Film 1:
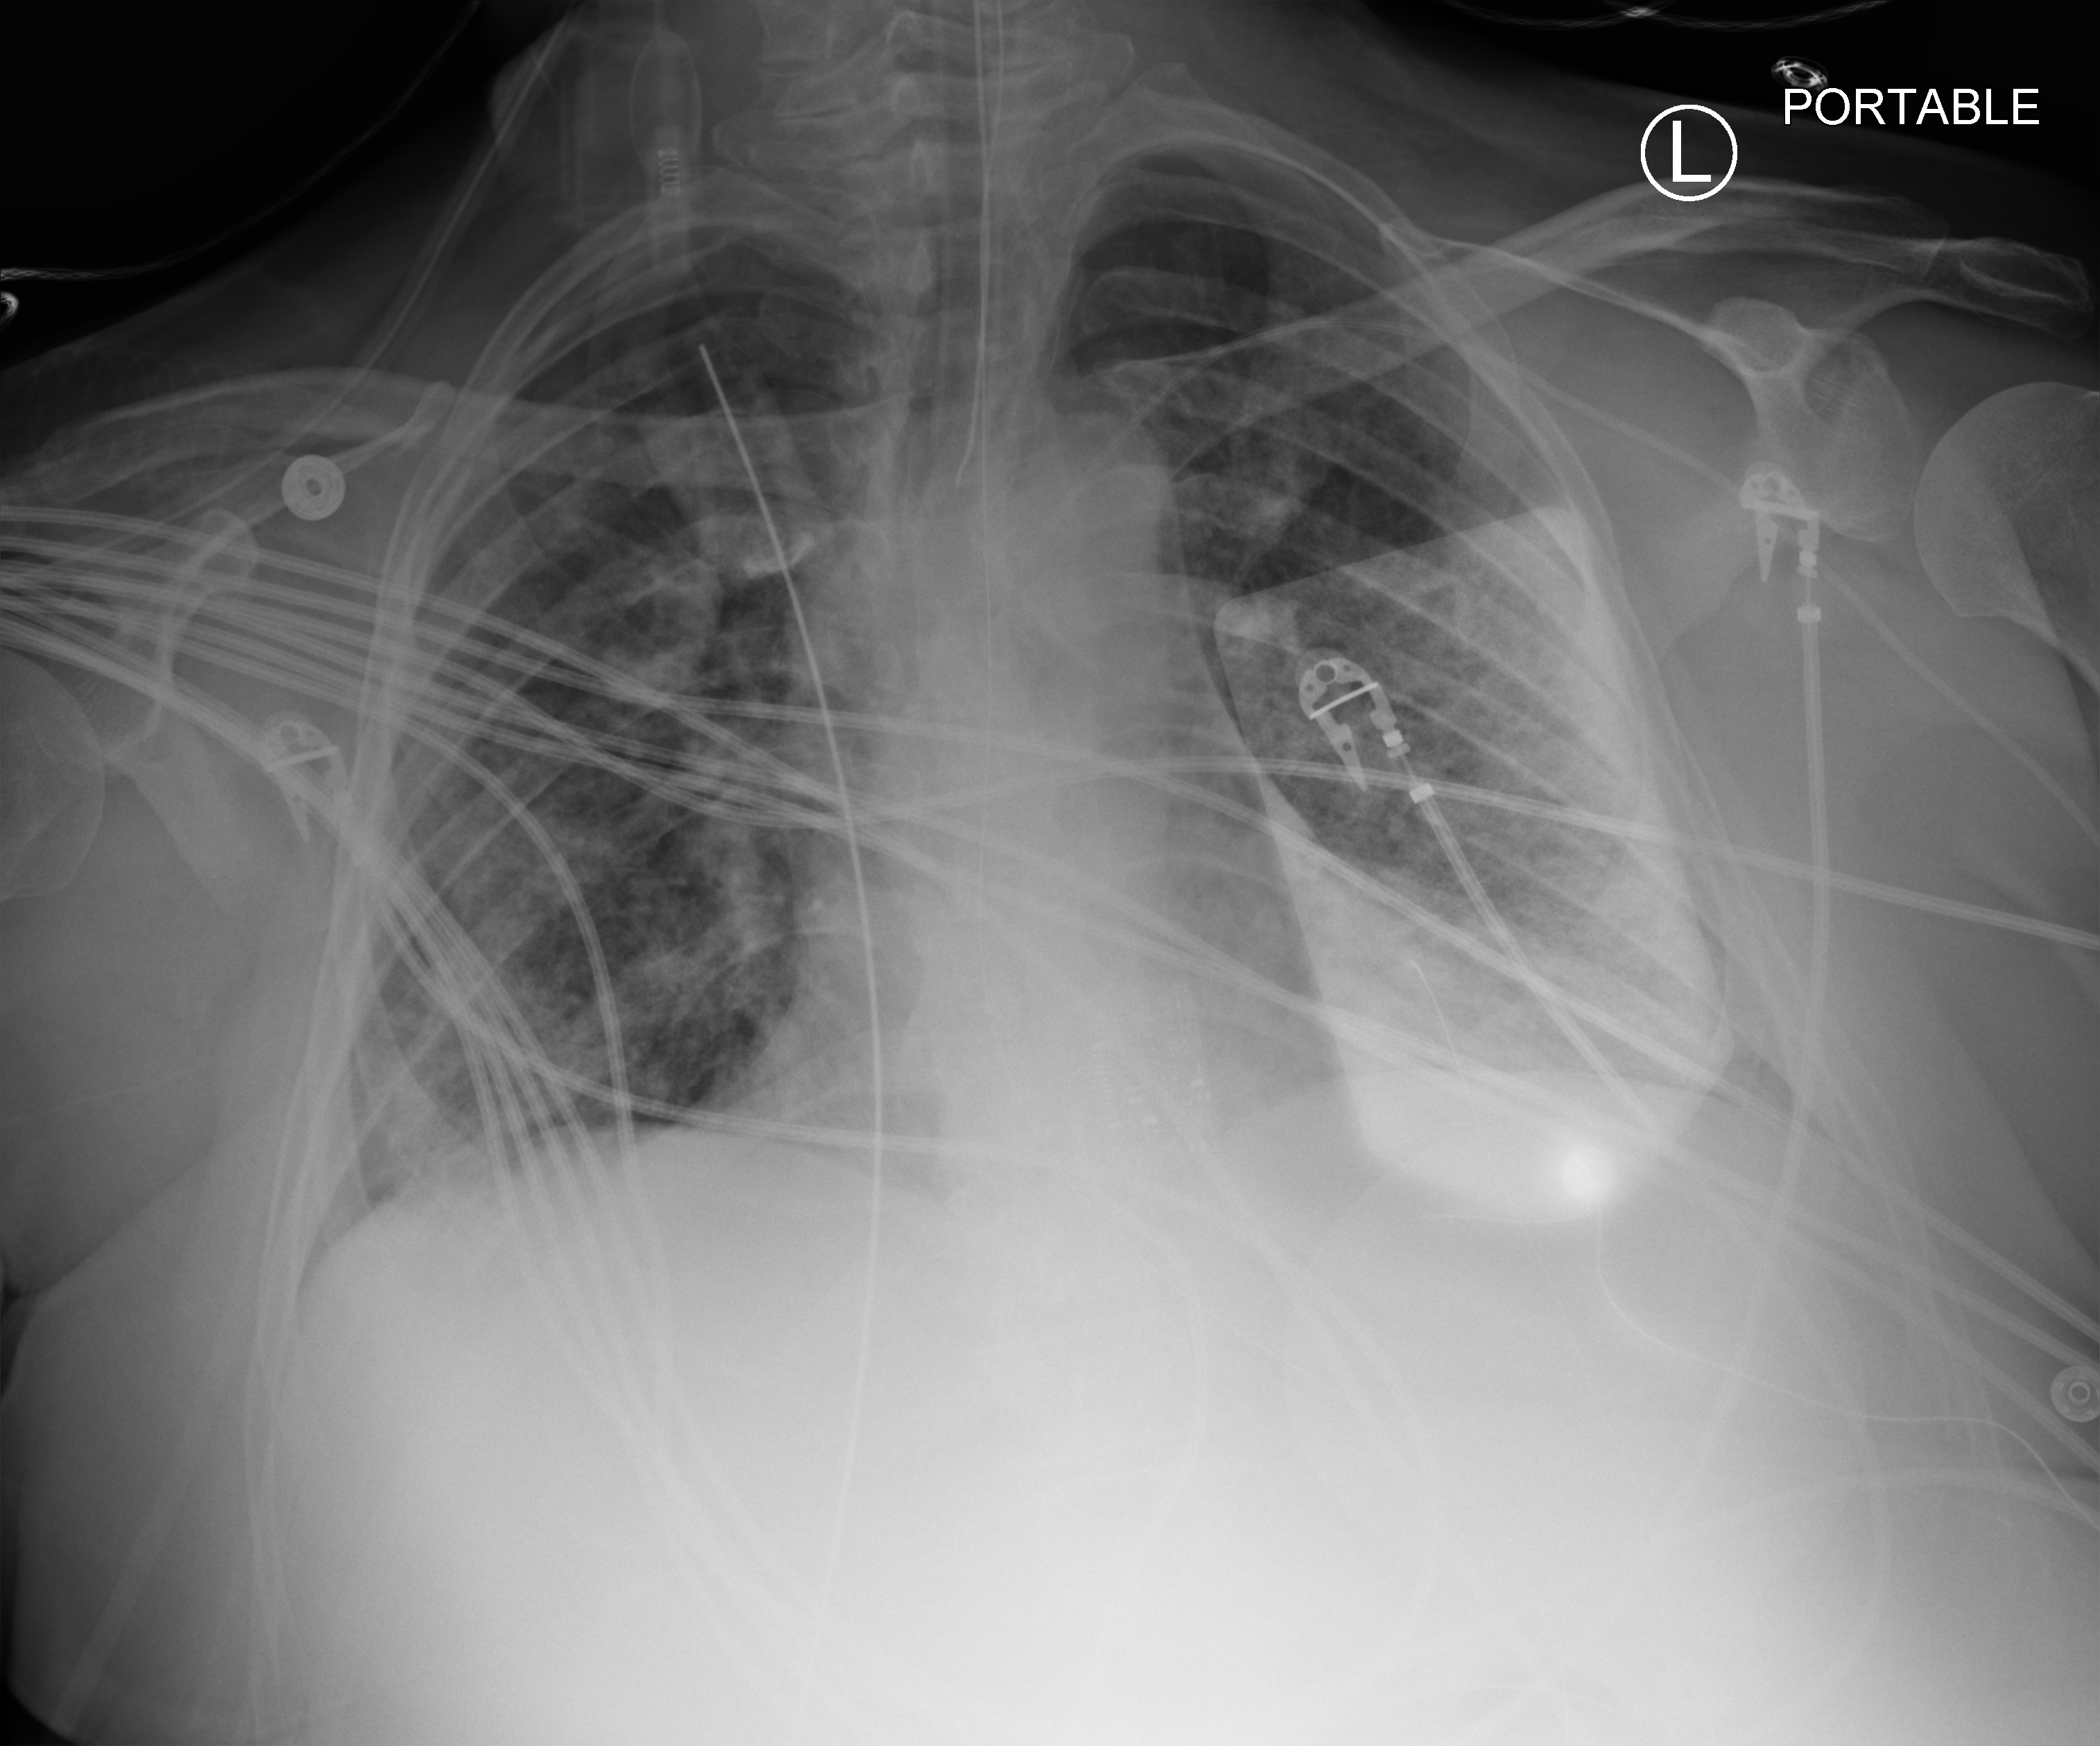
Frontal chest radiograph.
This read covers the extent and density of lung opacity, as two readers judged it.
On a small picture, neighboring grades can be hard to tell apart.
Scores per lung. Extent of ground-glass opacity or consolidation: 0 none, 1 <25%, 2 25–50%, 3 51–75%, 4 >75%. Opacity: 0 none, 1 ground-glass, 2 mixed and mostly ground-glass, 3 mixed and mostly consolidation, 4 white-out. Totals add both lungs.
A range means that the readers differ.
Right lung extent 3, opacity 1; left lung extent 3, opacity 1. Mean totals: extent 6 of 8, opacity 2 of 8.
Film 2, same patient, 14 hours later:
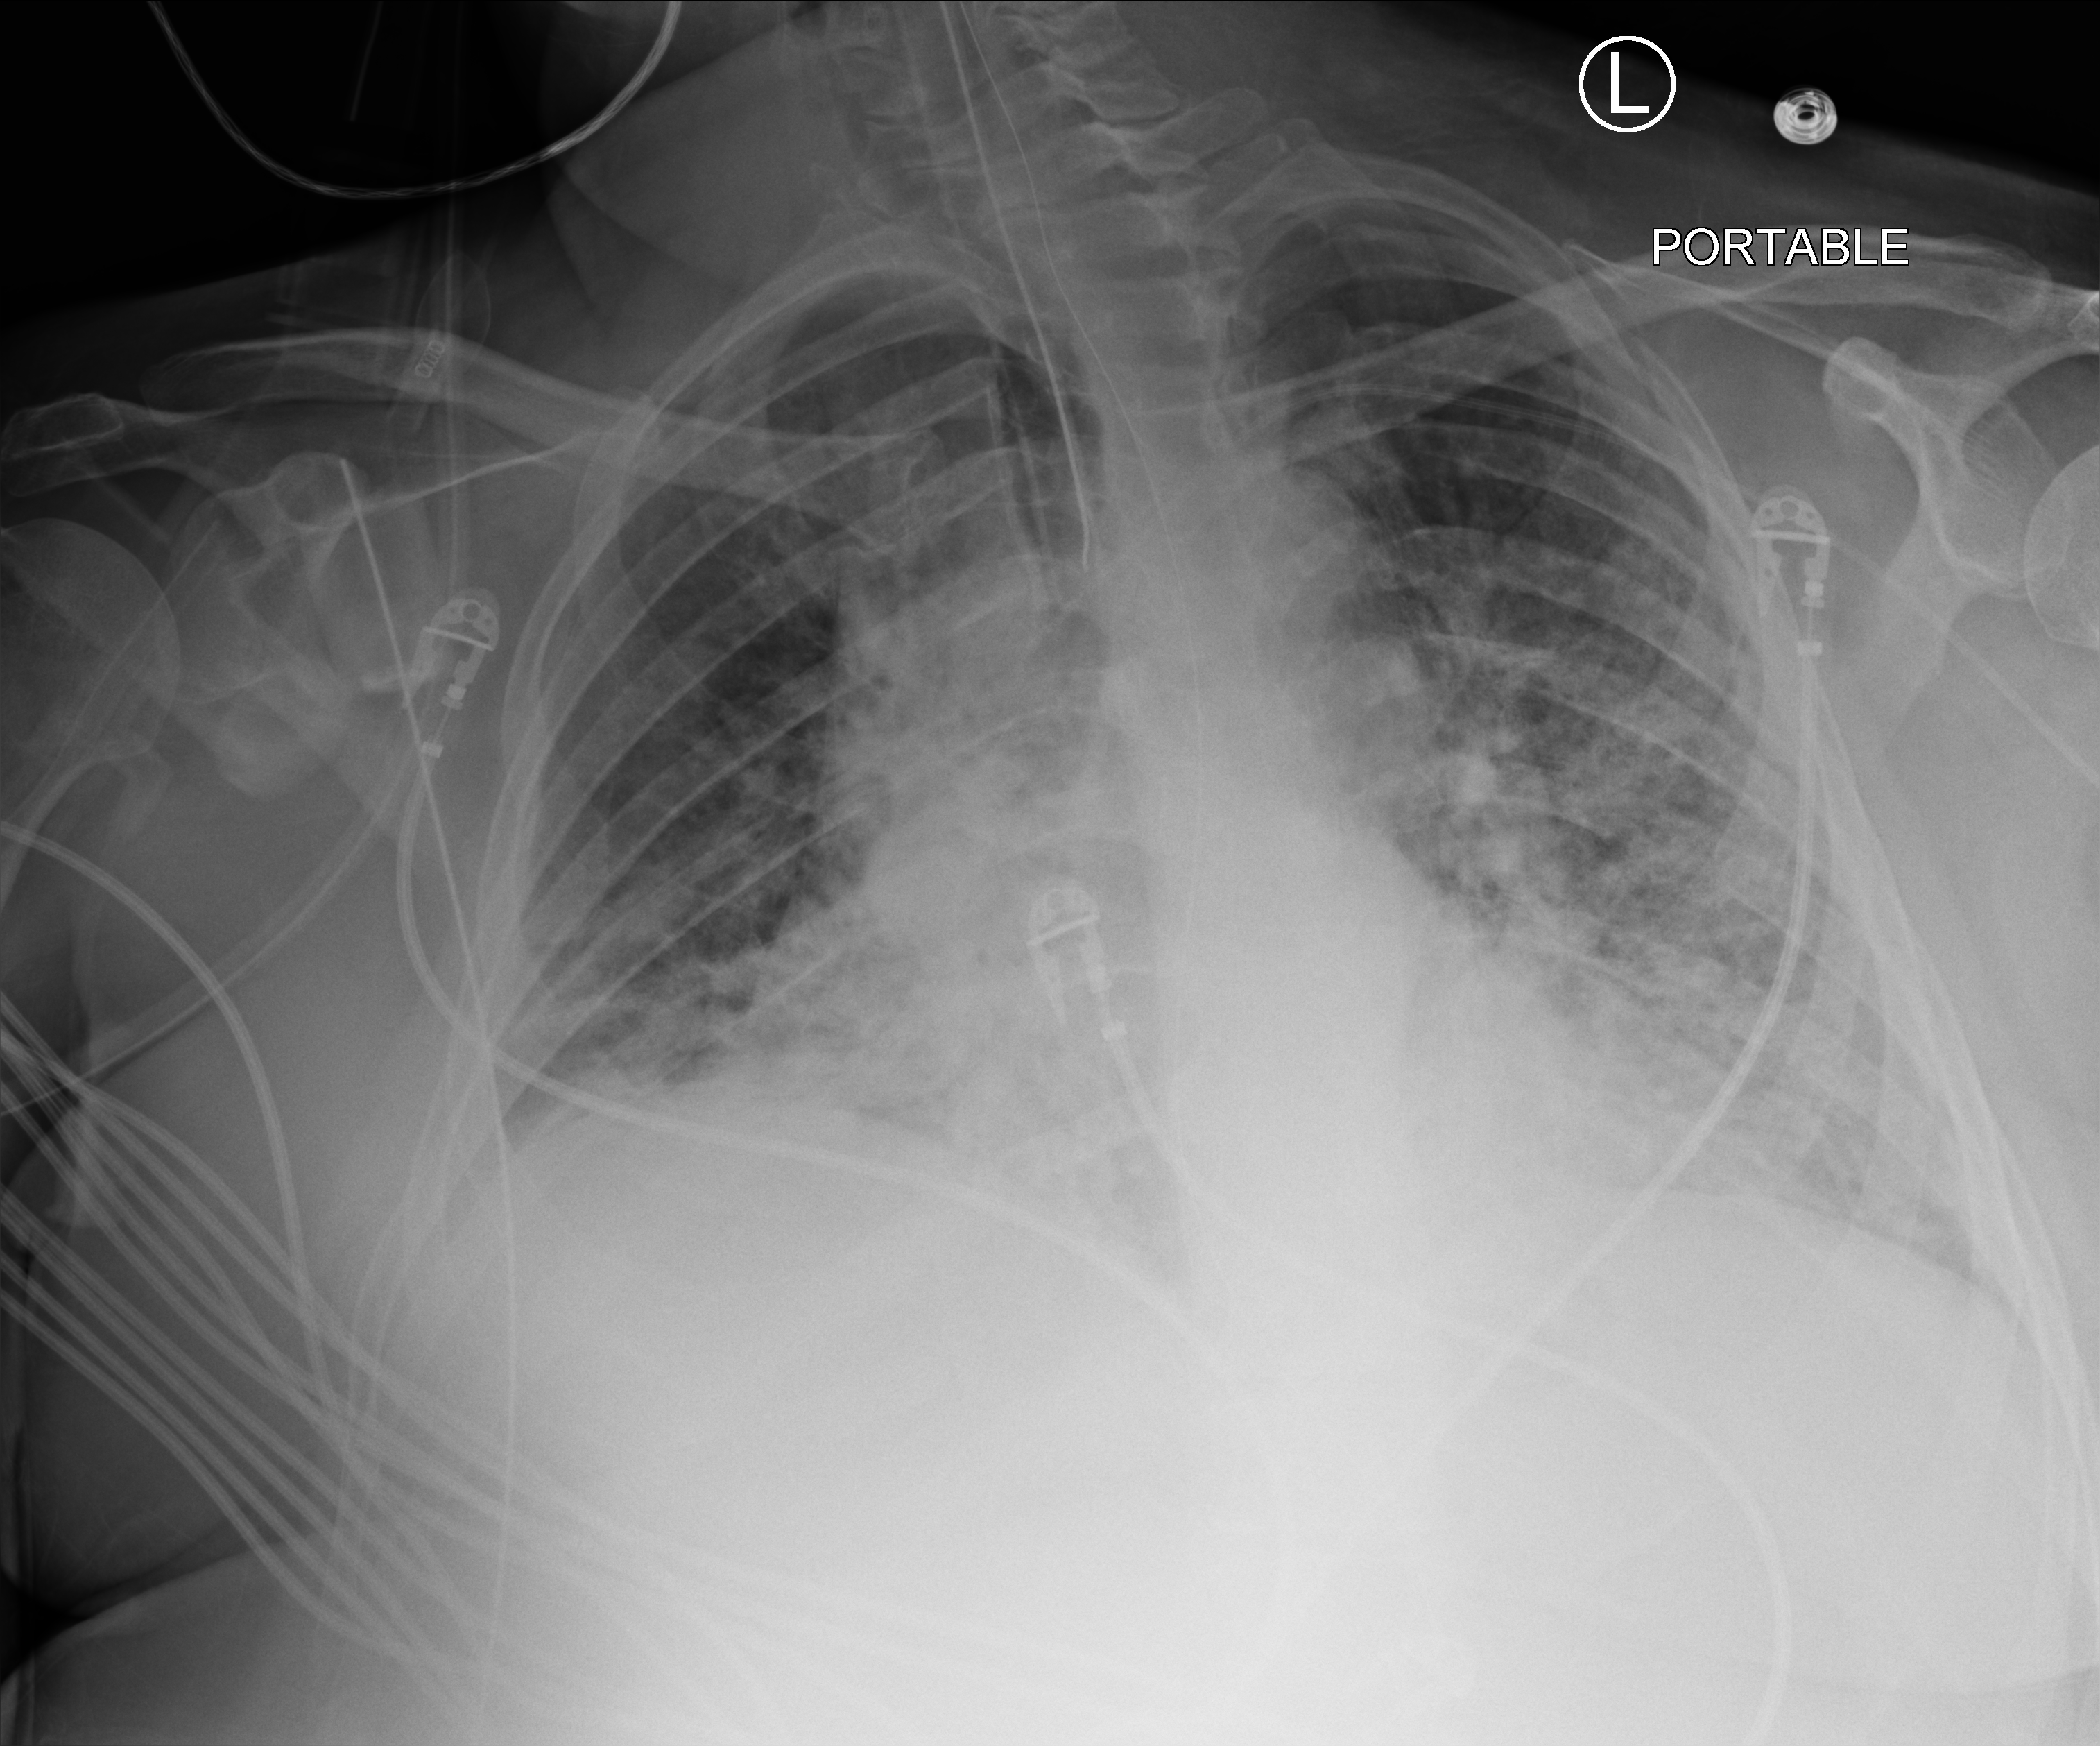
Right lung extent 2, opacity 1–2; left lung extent 3, opacity 1–2. Mean totals: extent 5 of 8, opacity 3 of 8.
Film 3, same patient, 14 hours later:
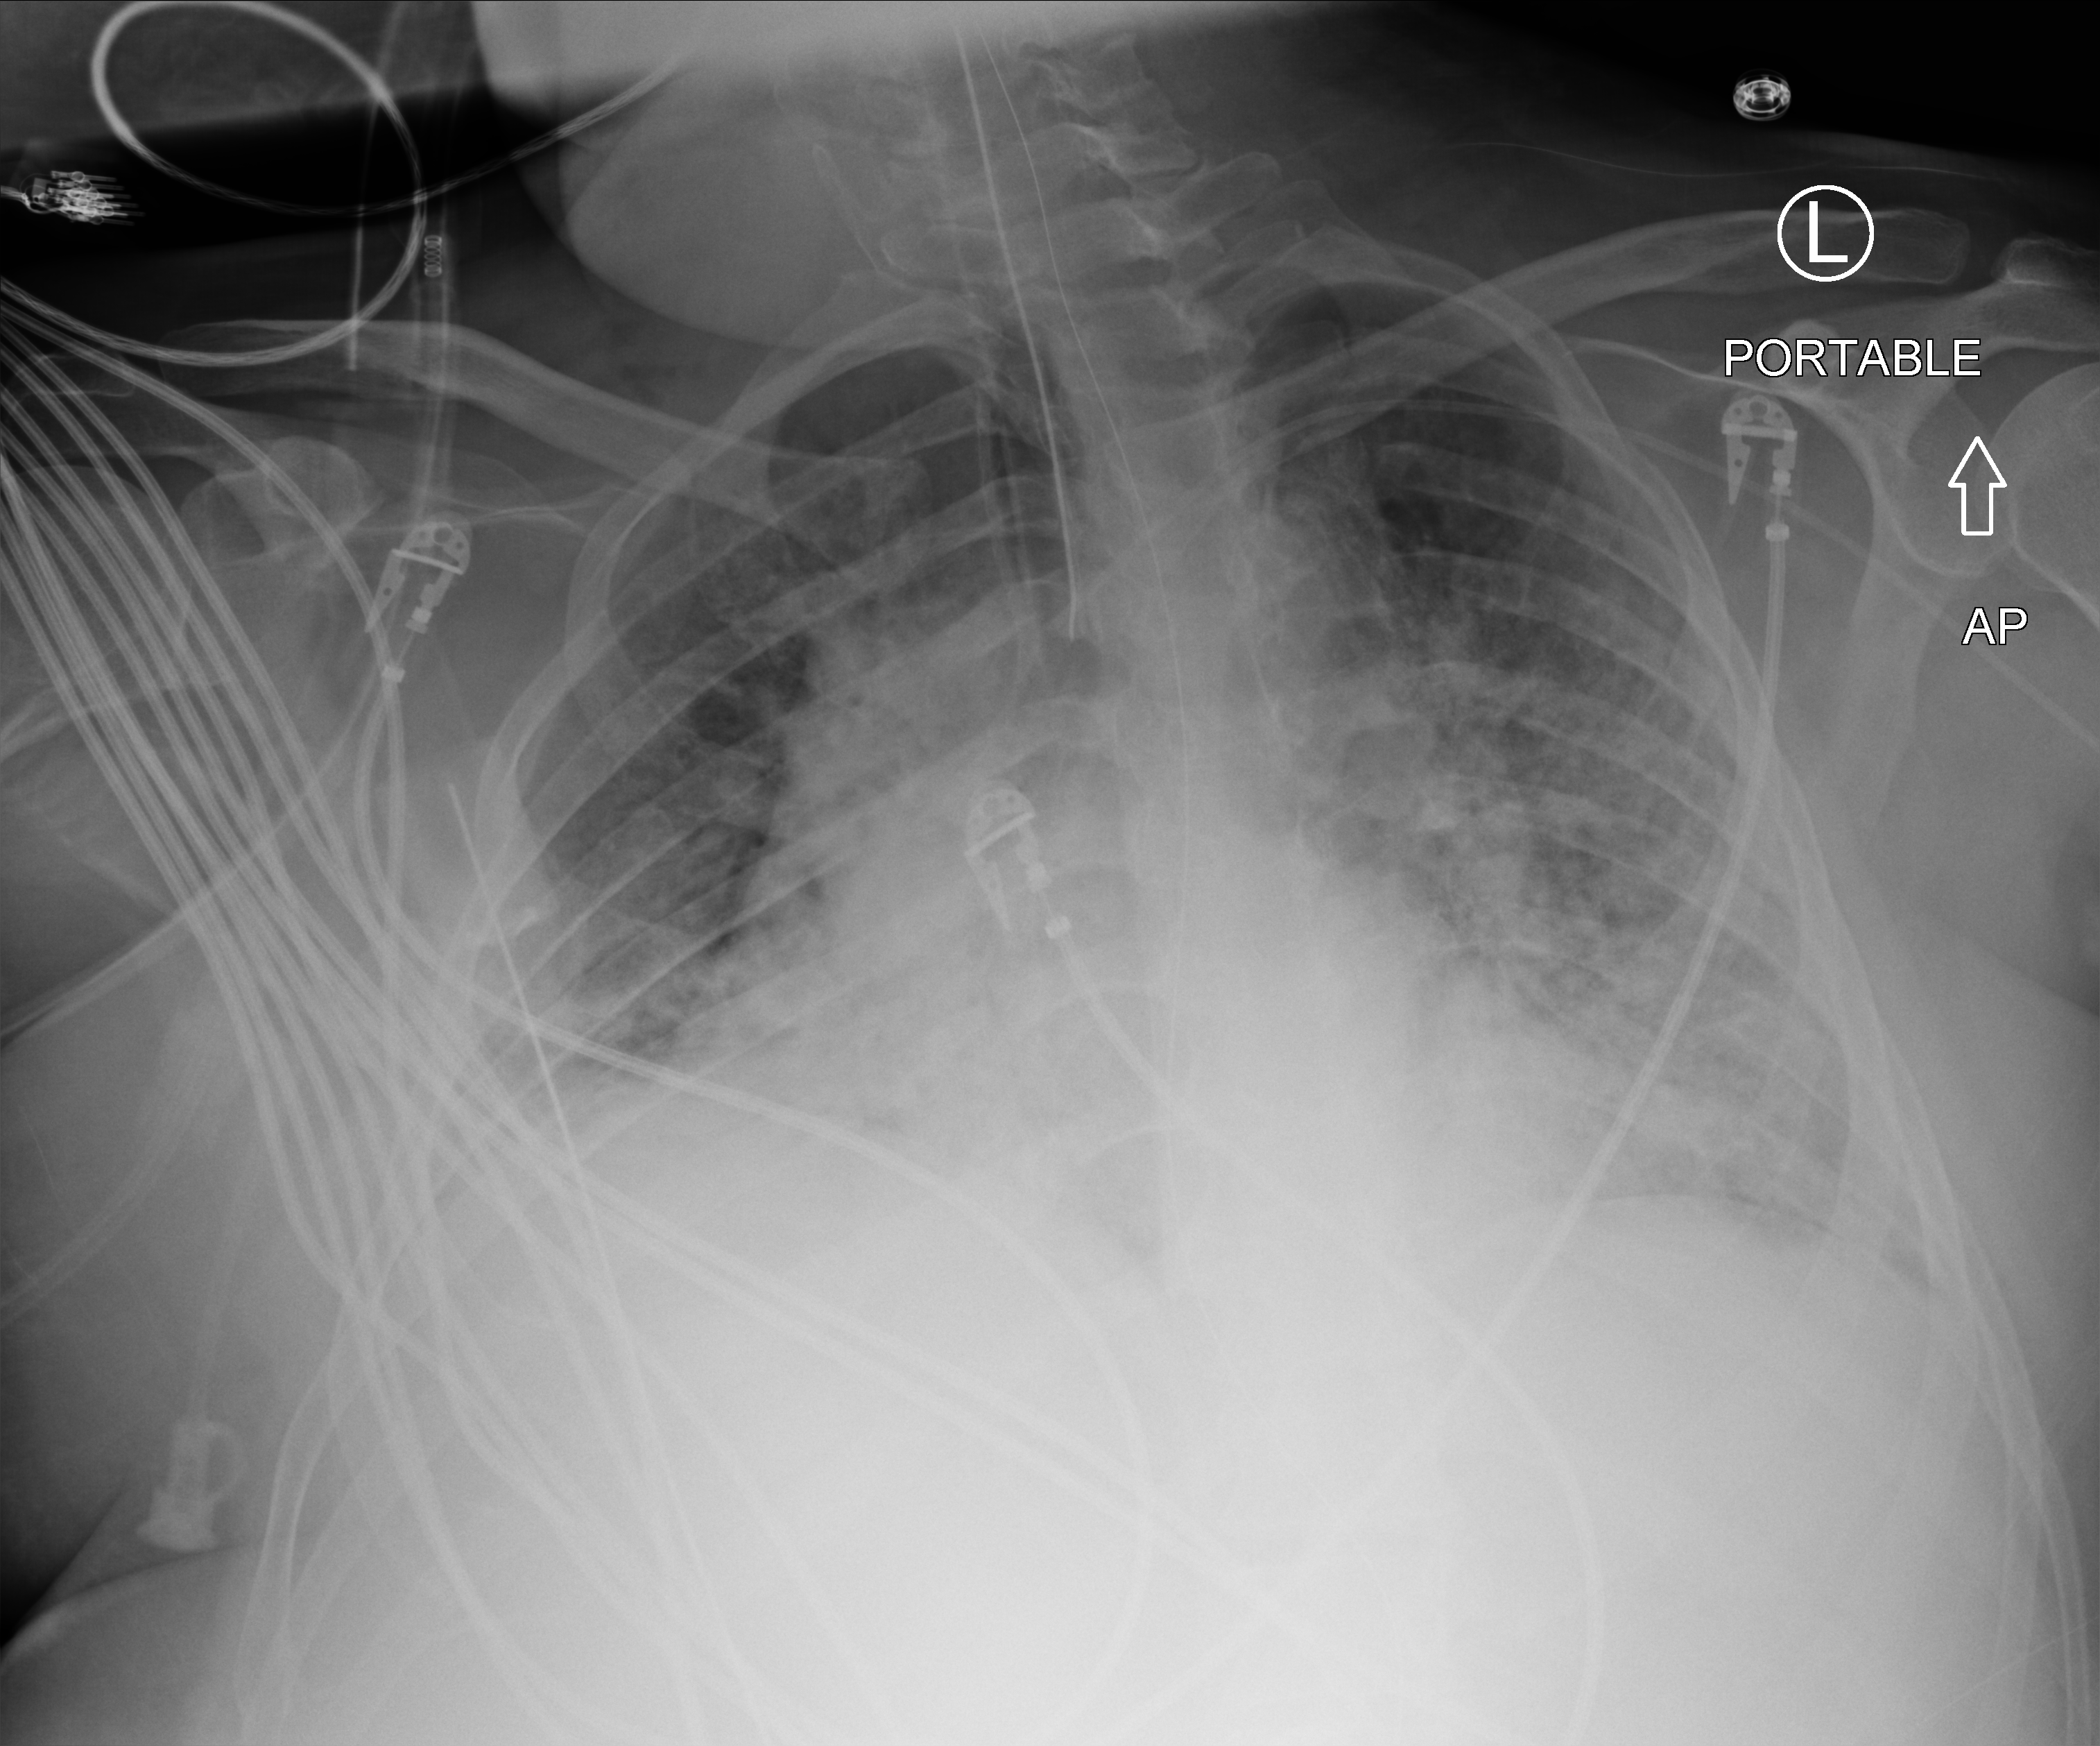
Right lung extent 2, opacity 1–2; left lung extent 3, opacity 1–2. Mean totals: extent 5 of 8, opacity 3 of 8.
From the first film to the last, mean total extent fell from 6 to 5 of 8.